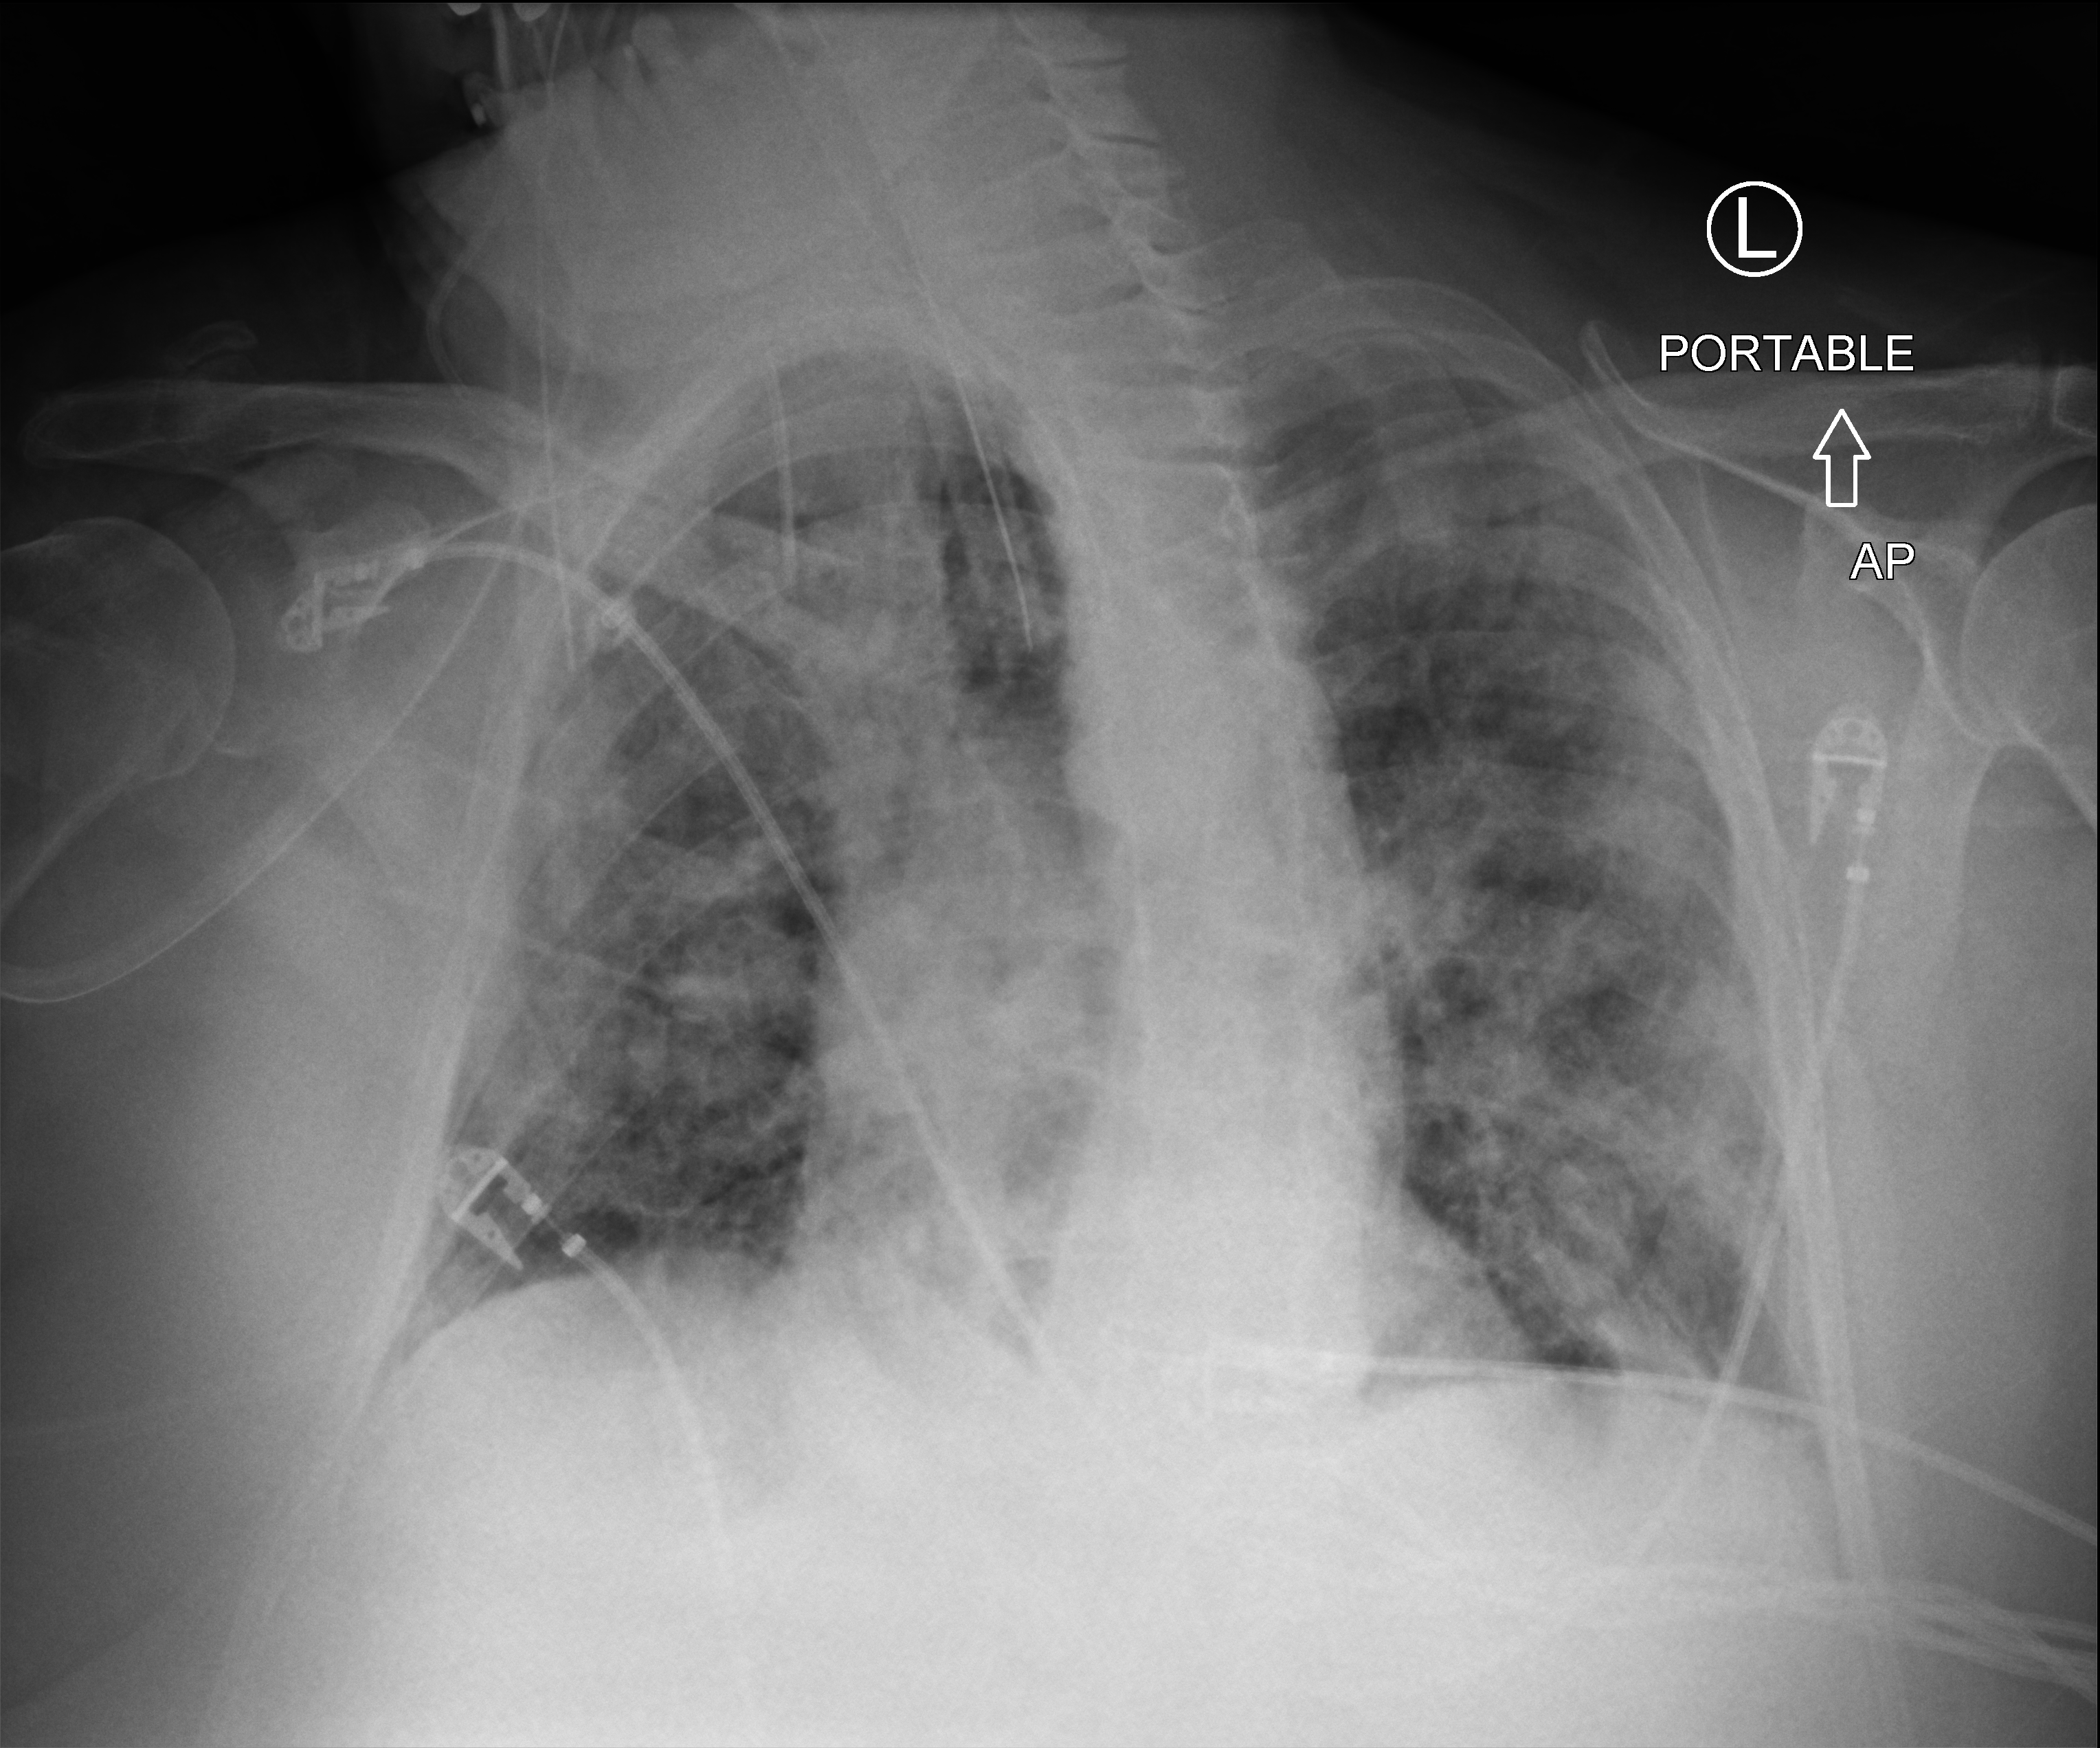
Frontal chest radiograph.
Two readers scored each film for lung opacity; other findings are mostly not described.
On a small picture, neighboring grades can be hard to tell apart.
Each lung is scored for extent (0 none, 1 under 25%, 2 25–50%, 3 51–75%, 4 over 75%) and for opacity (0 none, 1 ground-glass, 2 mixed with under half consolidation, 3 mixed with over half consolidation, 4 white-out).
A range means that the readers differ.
Right lung extent 4, opacity 2; left lung extent 4, opacity 2. Mean totals: extent 8 of 8, opacity 4 of 8.